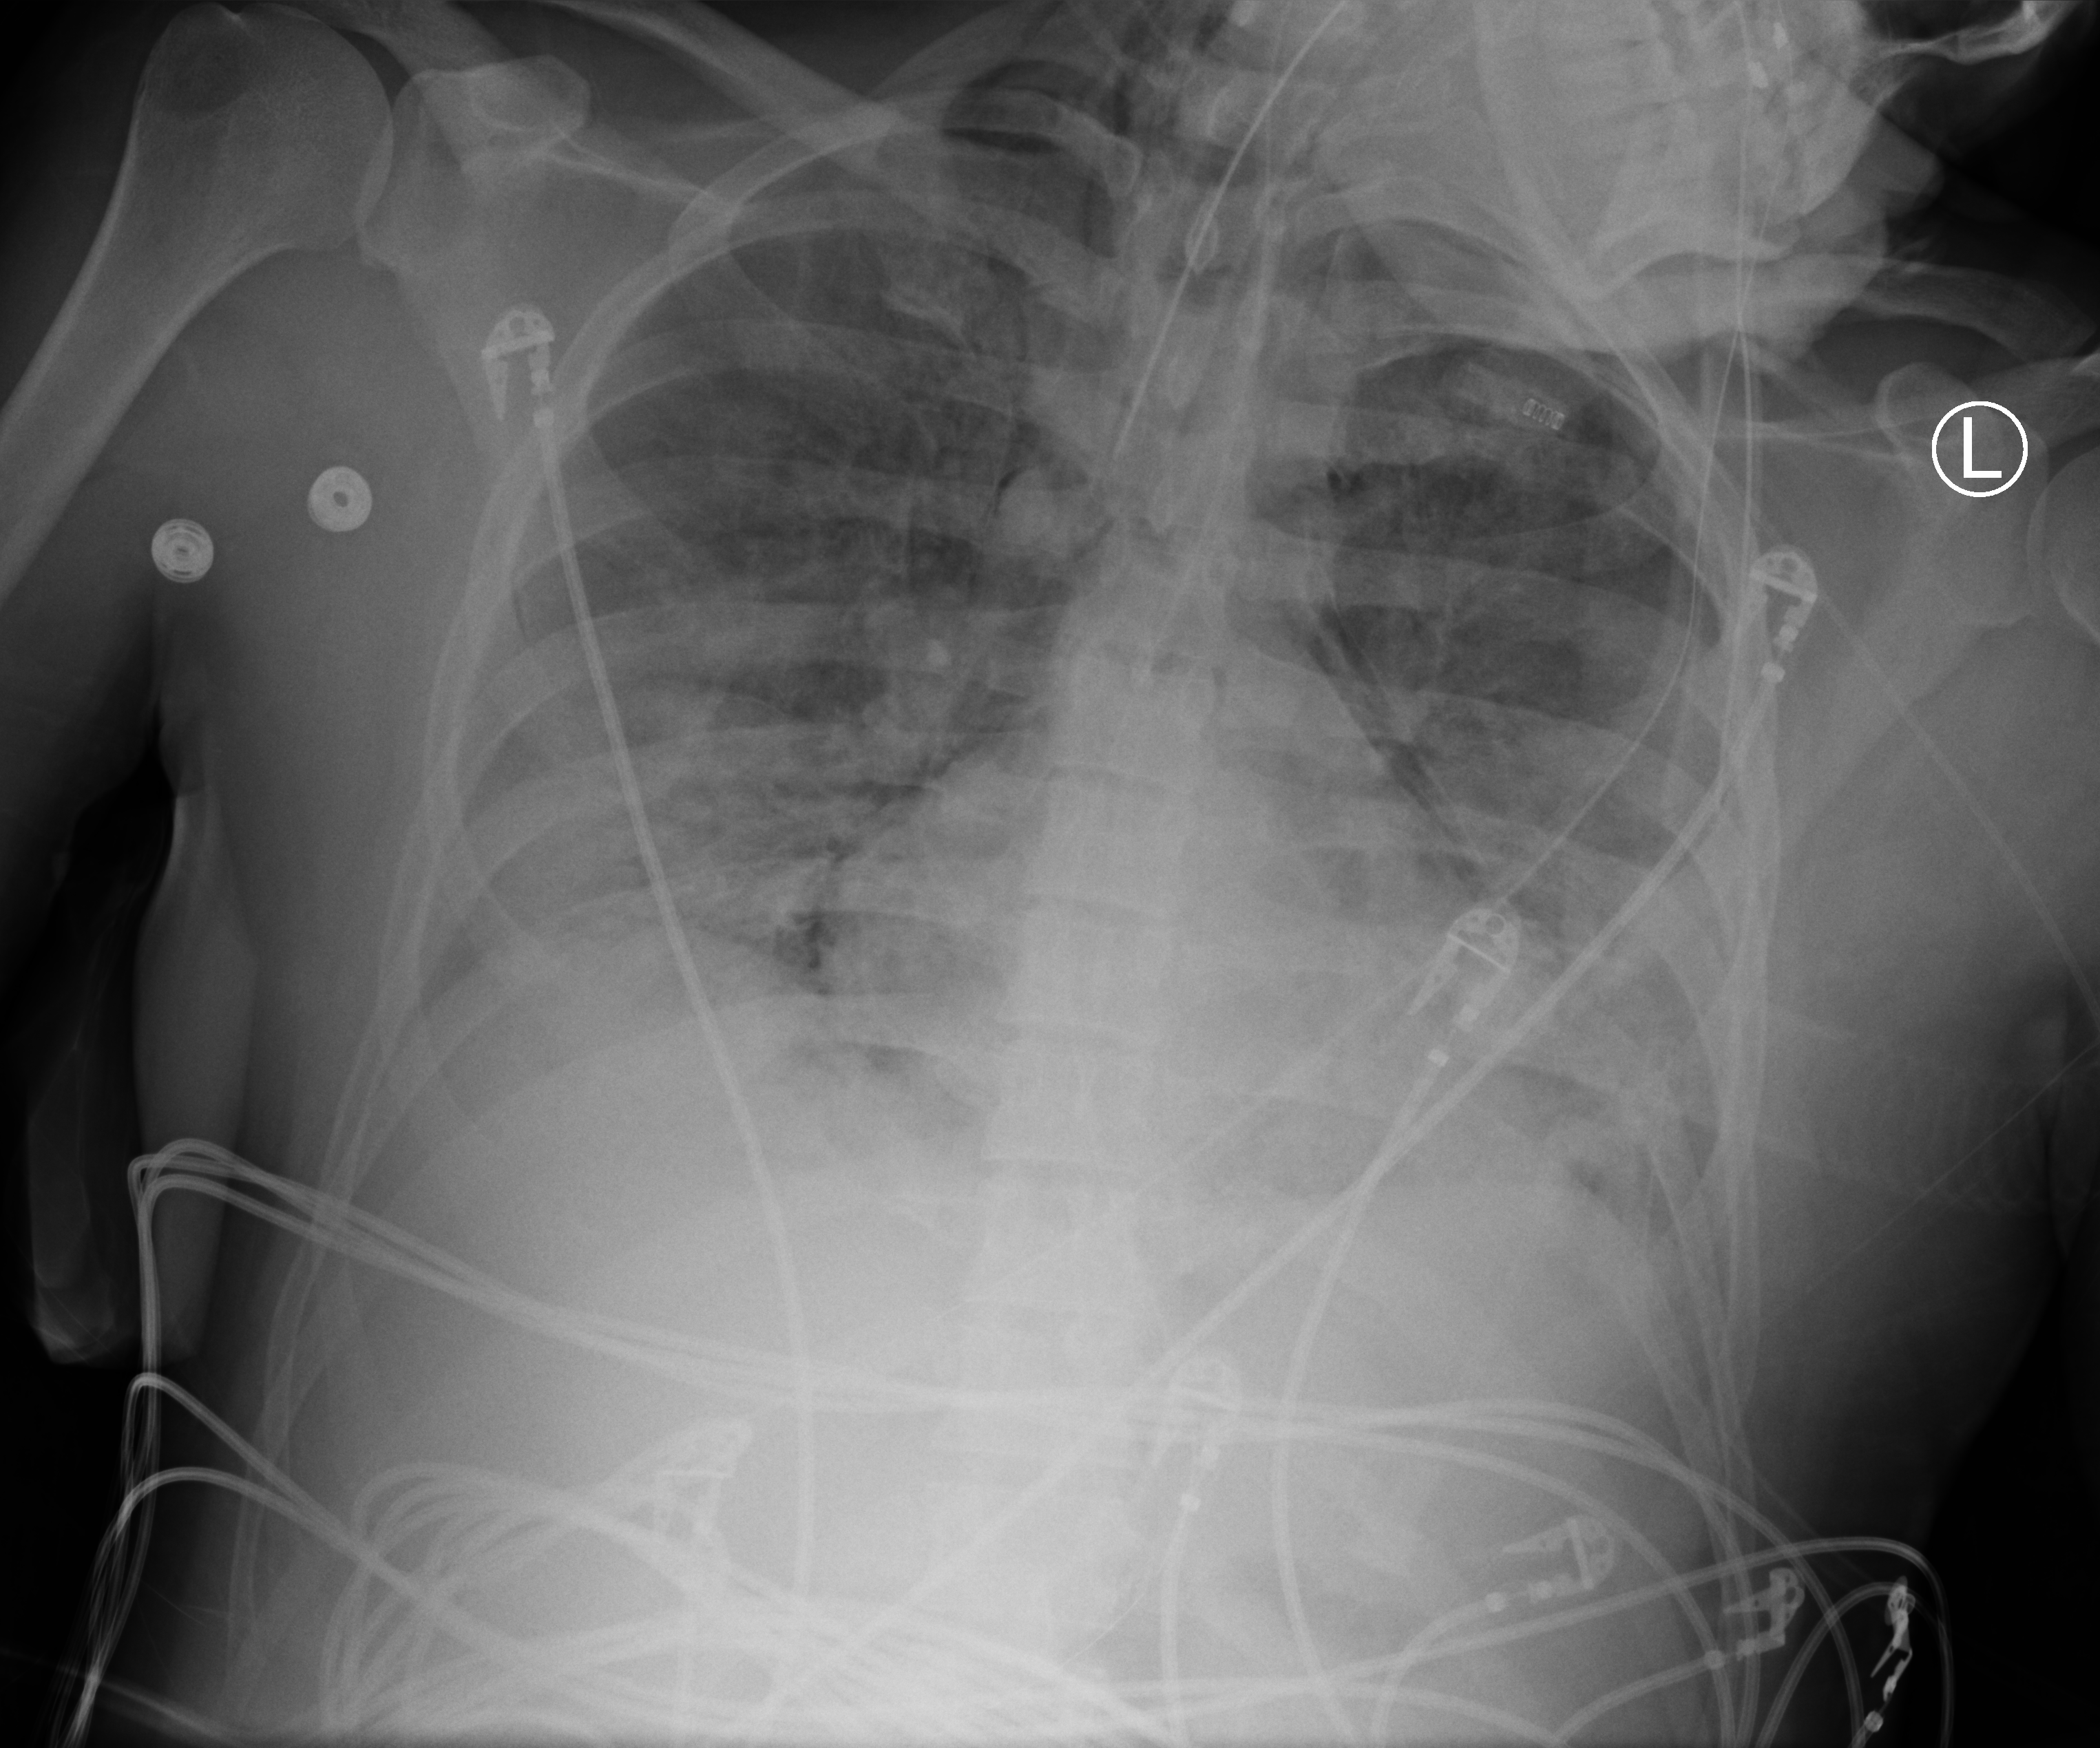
Frontal chest film.
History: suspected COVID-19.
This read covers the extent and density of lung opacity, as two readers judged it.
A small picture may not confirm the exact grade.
Right lung: mixed opacity, mostly consolidation, involving over 75%. Left lung: one reader saw mixed opacity, mostly ground-glass, involving over 75%; the other saw mixed opacity, mostly consolidation, involving over 75%.